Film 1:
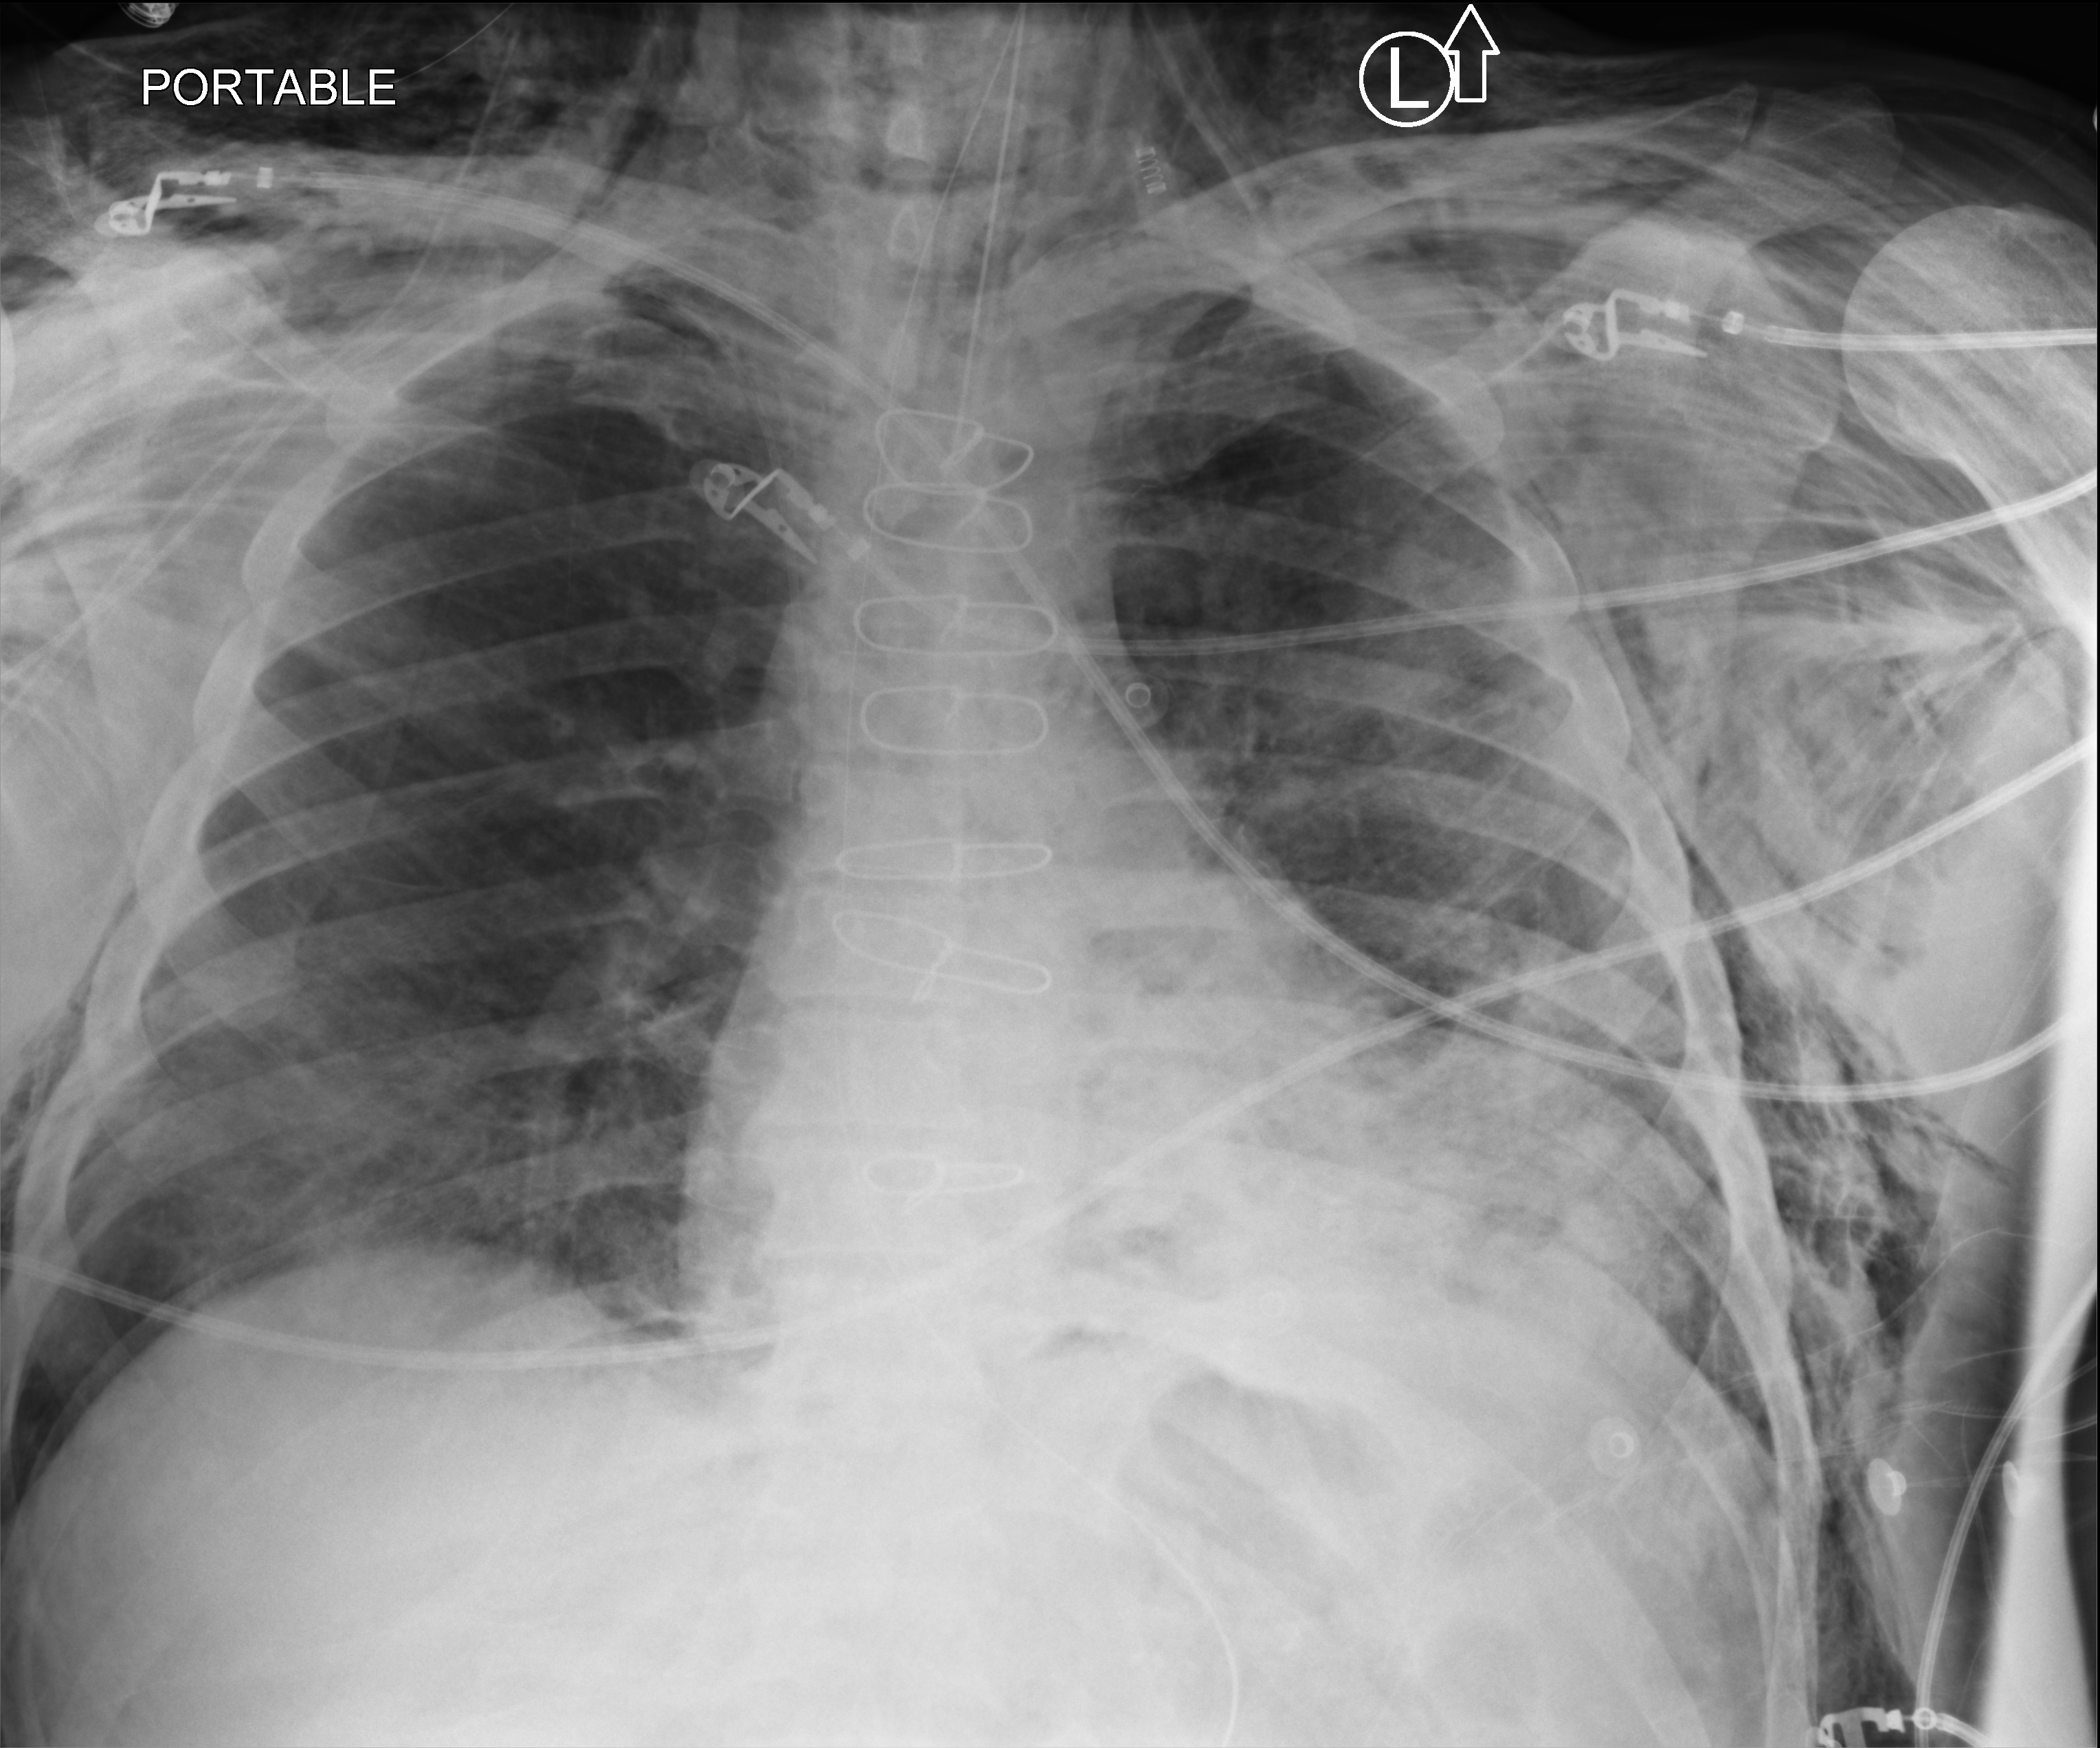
Chest X-ray, frontal view.
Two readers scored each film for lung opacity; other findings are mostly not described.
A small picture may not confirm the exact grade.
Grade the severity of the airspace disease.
Right lung: ground-glass opacity, involving under 25%. Left lung: mixed opacity, mostly ground-glass, involving 25–50%.
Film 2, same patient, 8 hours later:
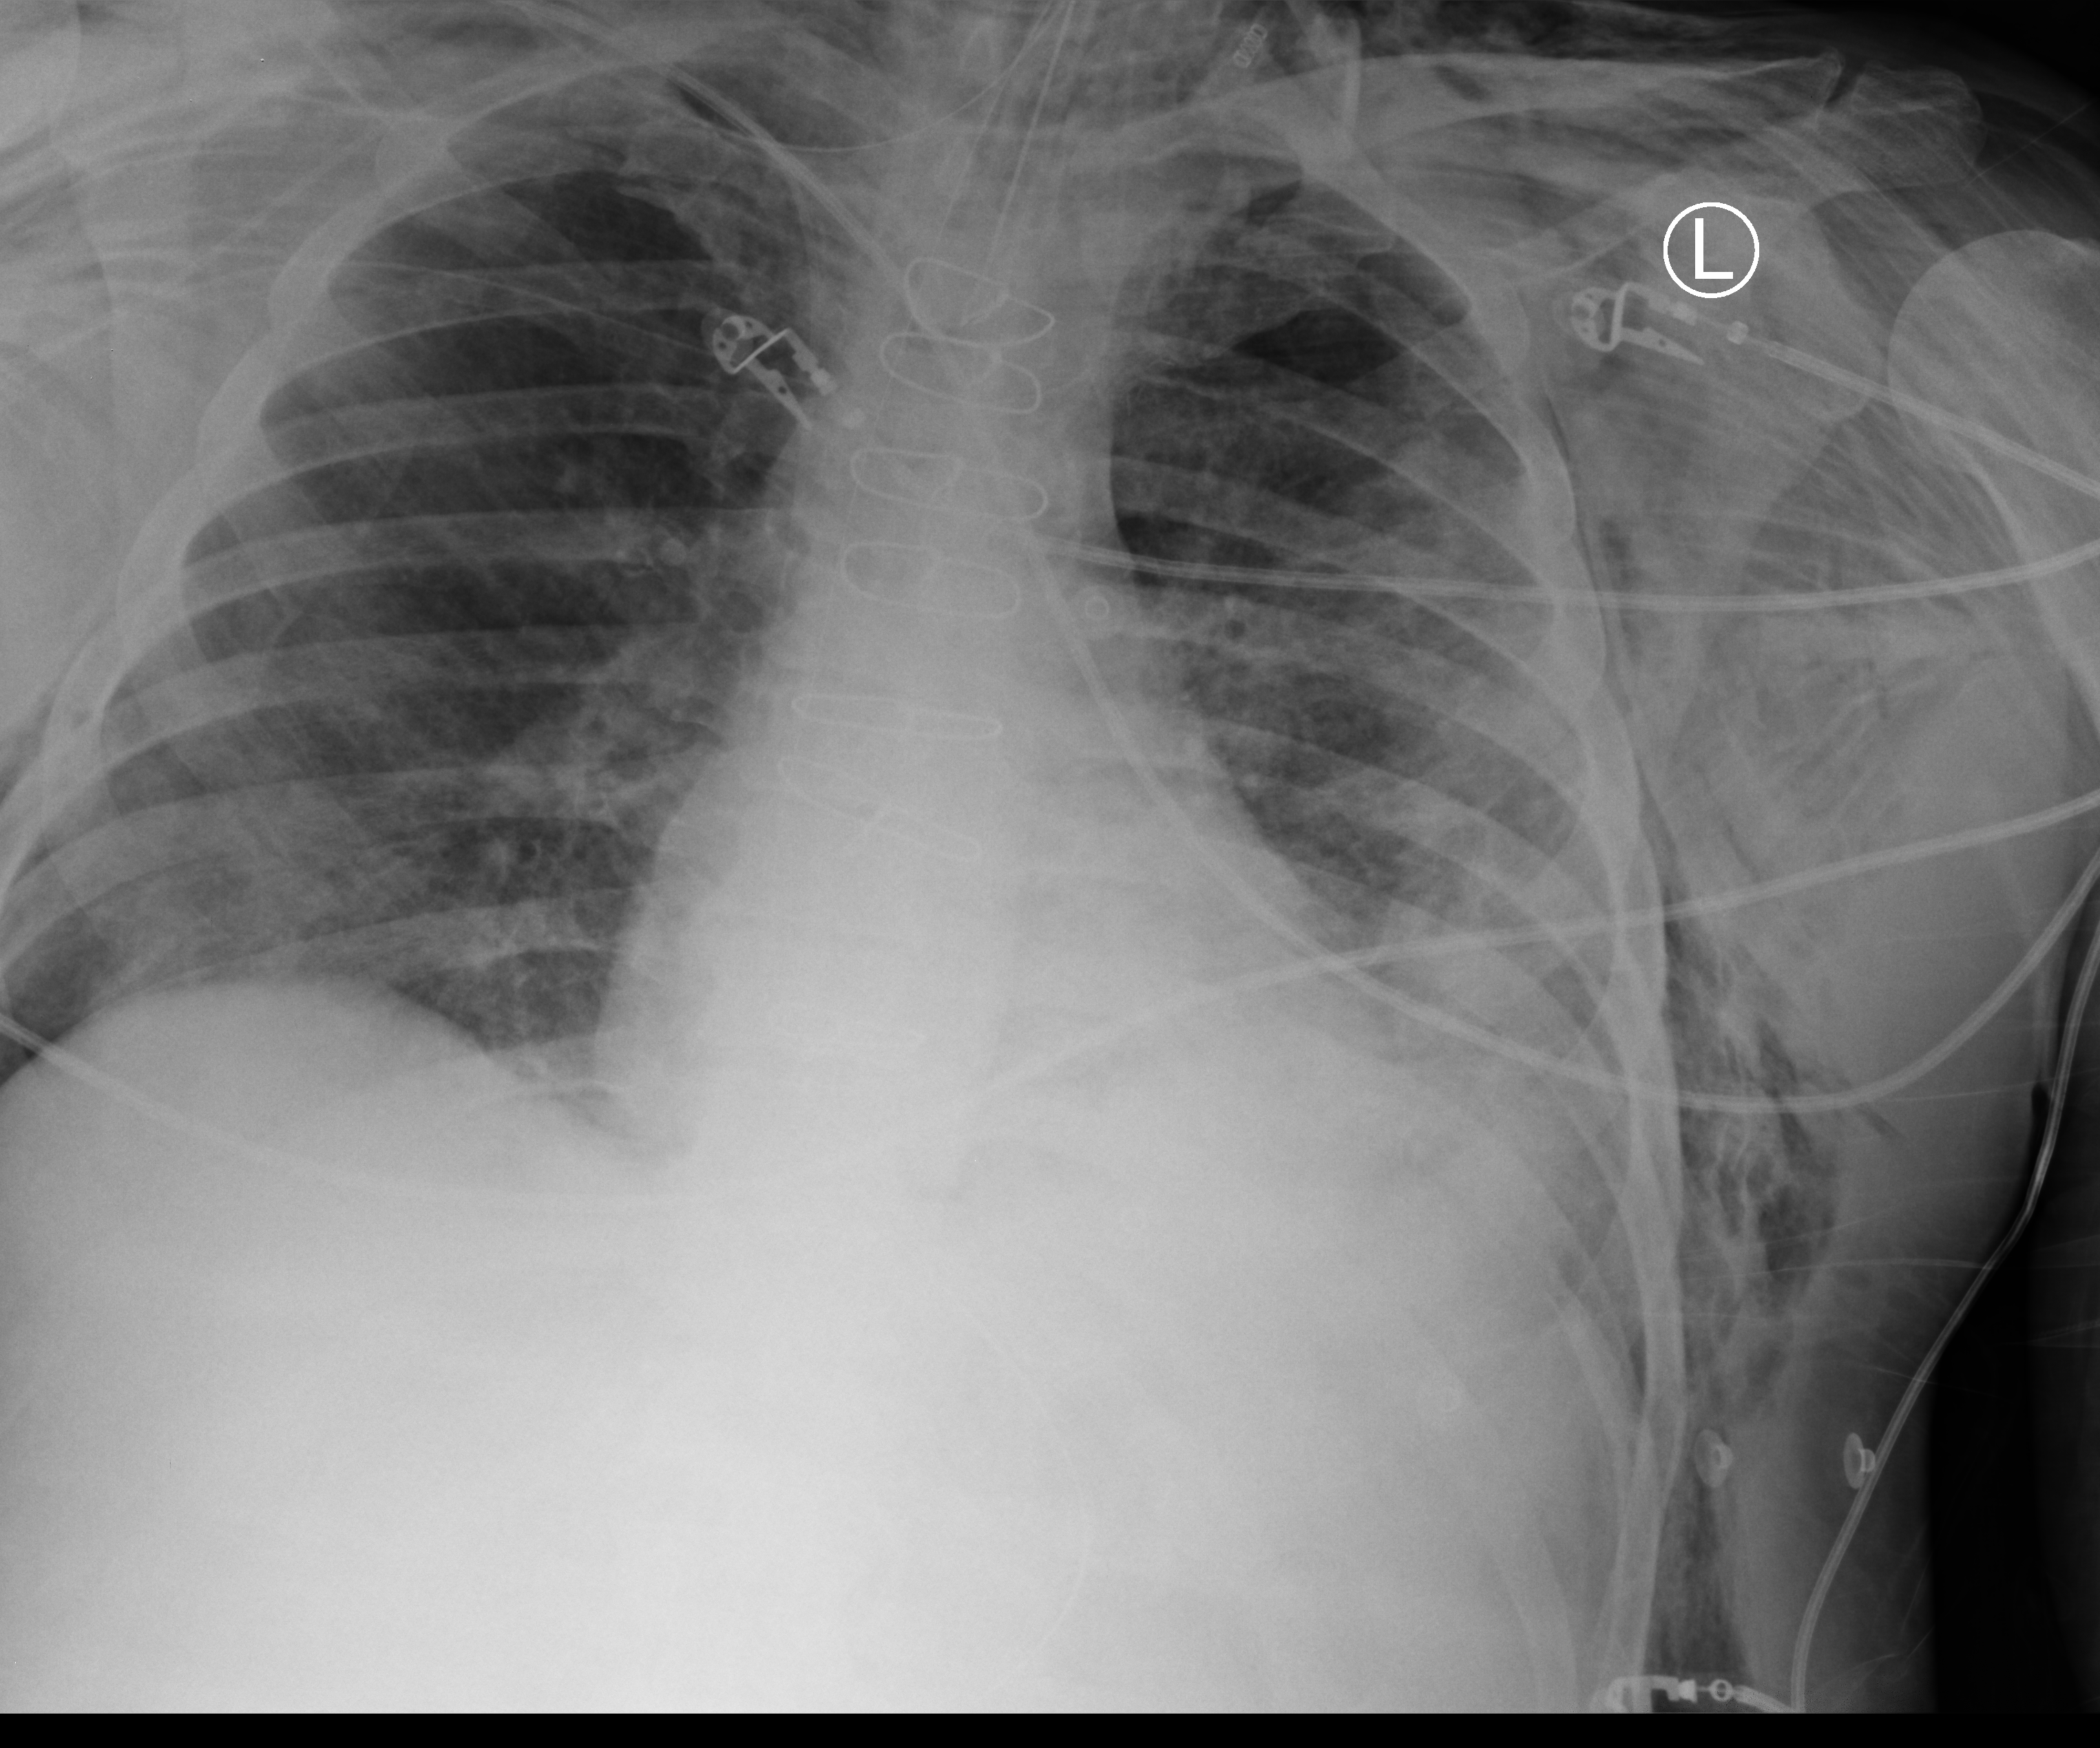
Right lung: ground-glass opacity, involving 25–50%. Left lung: mixed opacity, mostly ground-glass, involving 51–75%.
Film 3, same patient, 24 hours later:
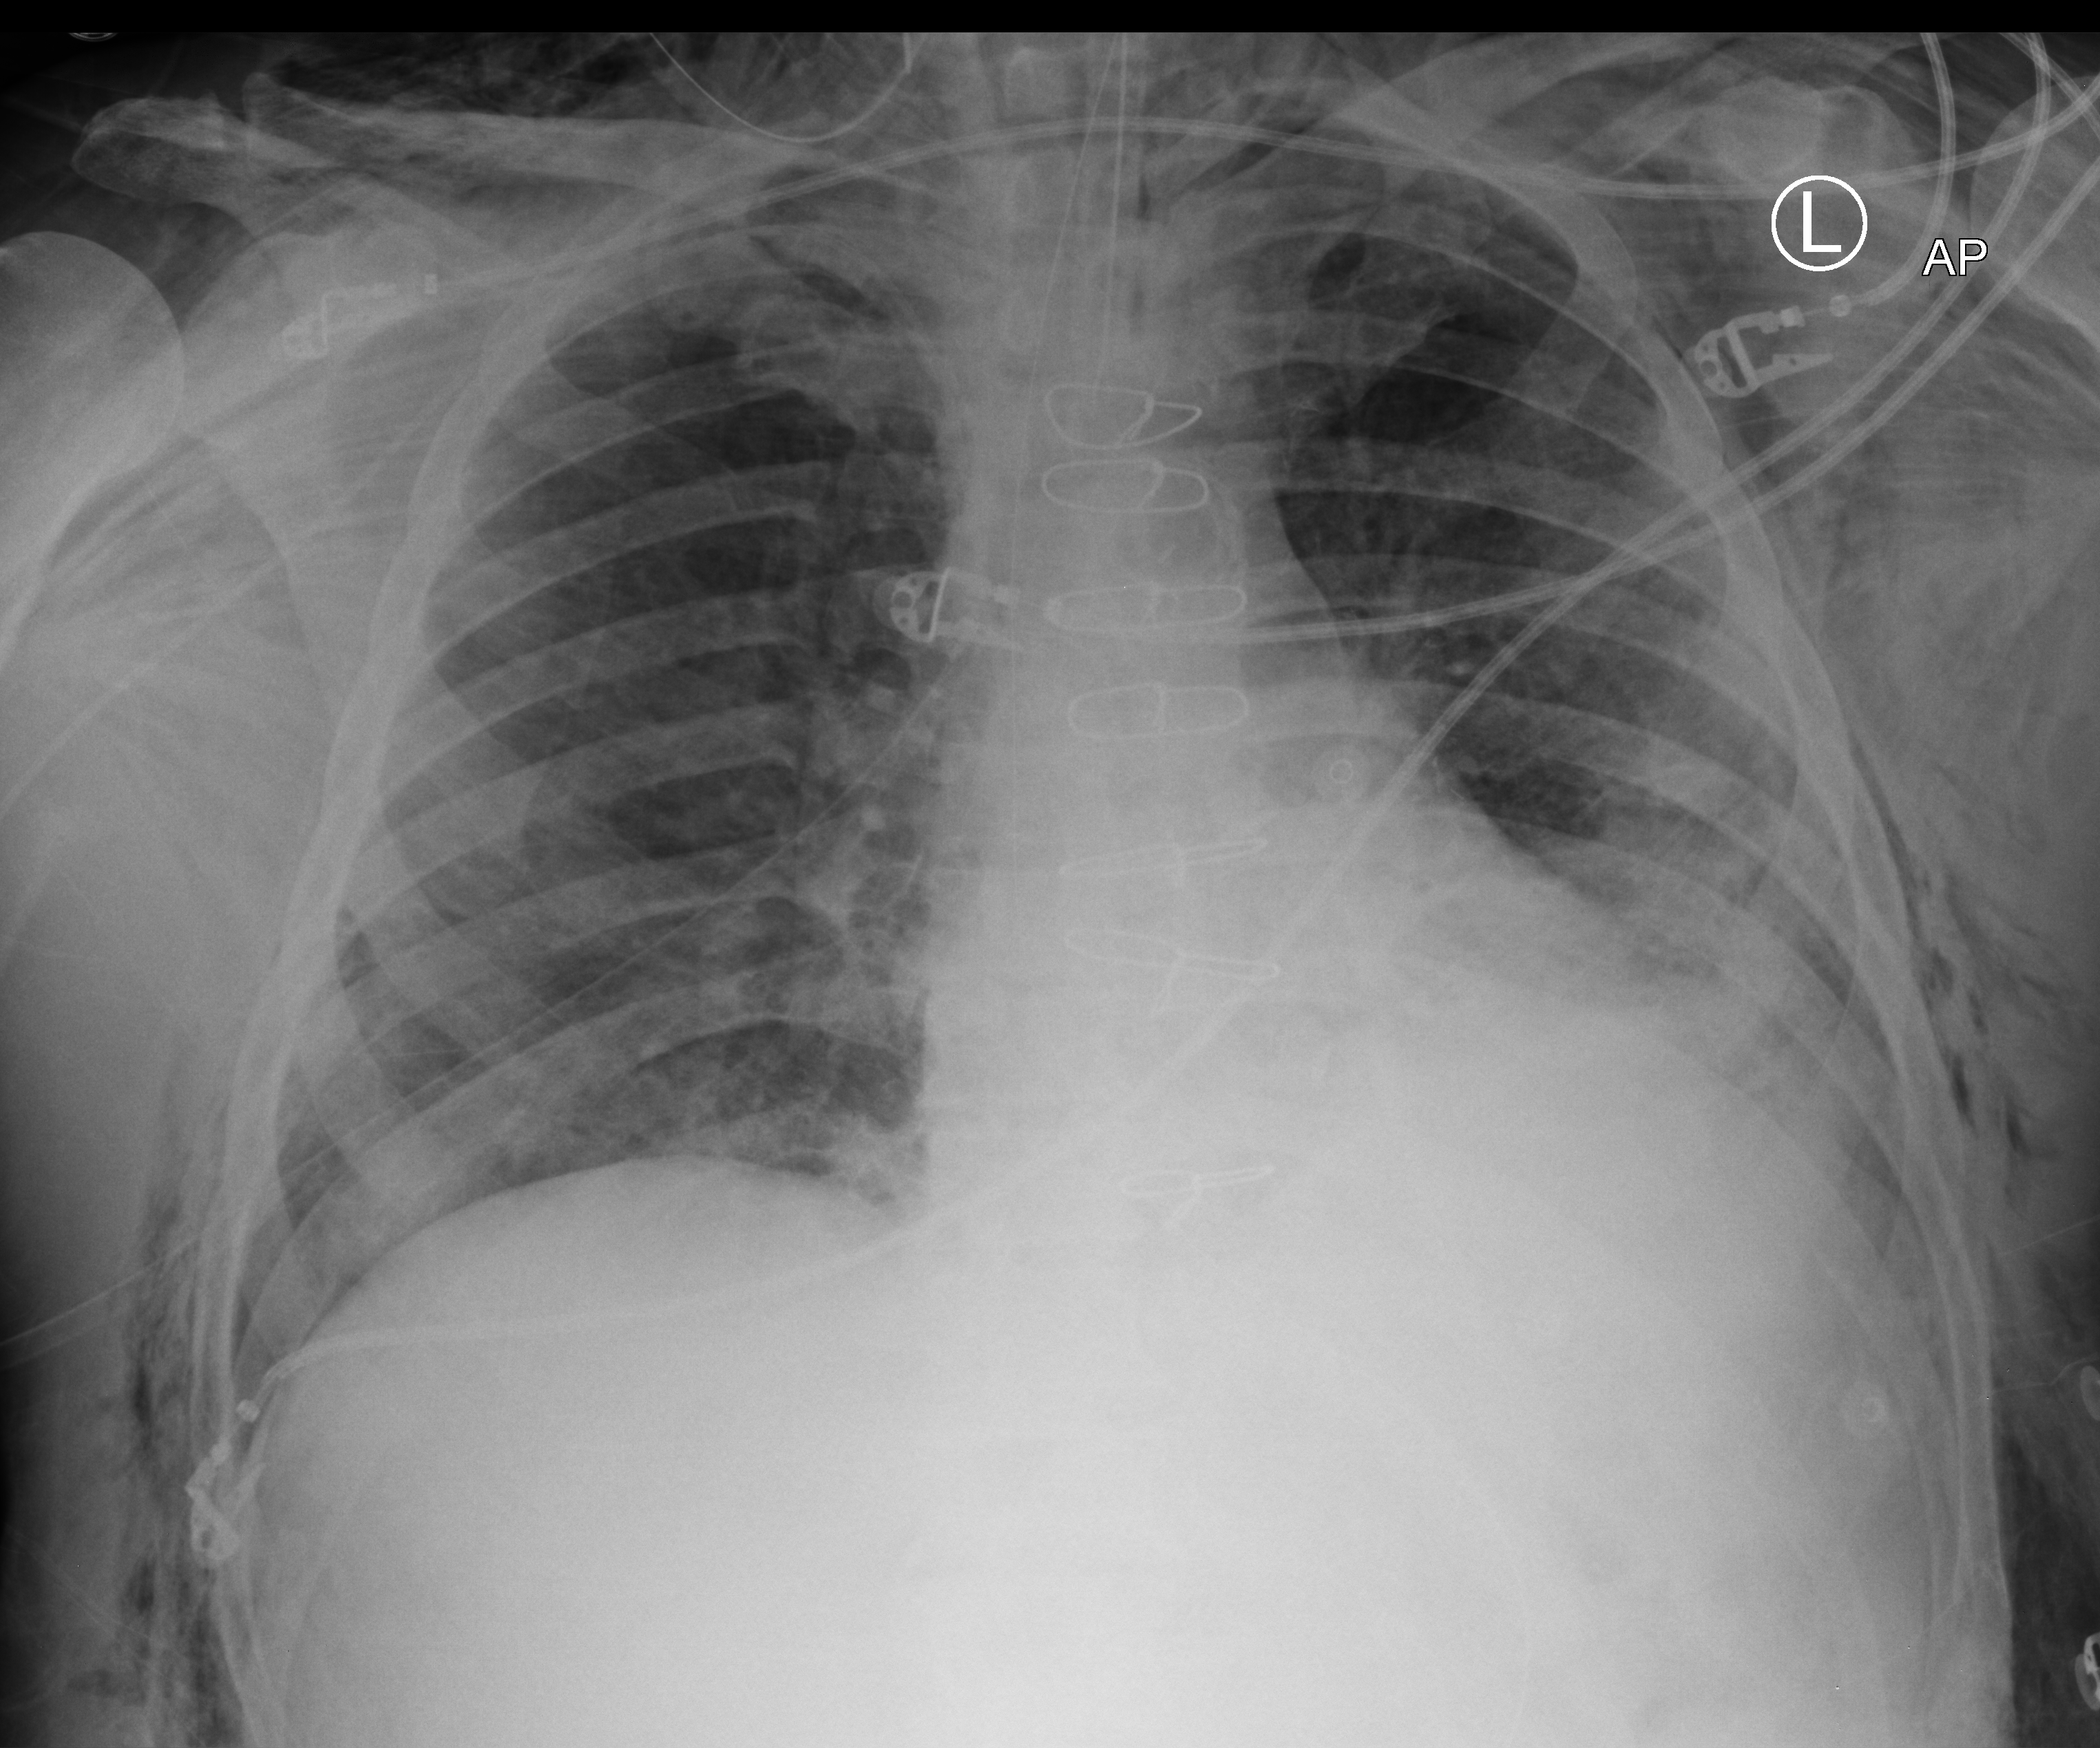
Right lung: ground-glass opacity, involving up to 50% (readers differ). Left lung: mixed opacity, mostly ground-glass, involving 25–75% (readers differ).
Mean total extent rose from 3 of 8 on the first film to 4 on the last.